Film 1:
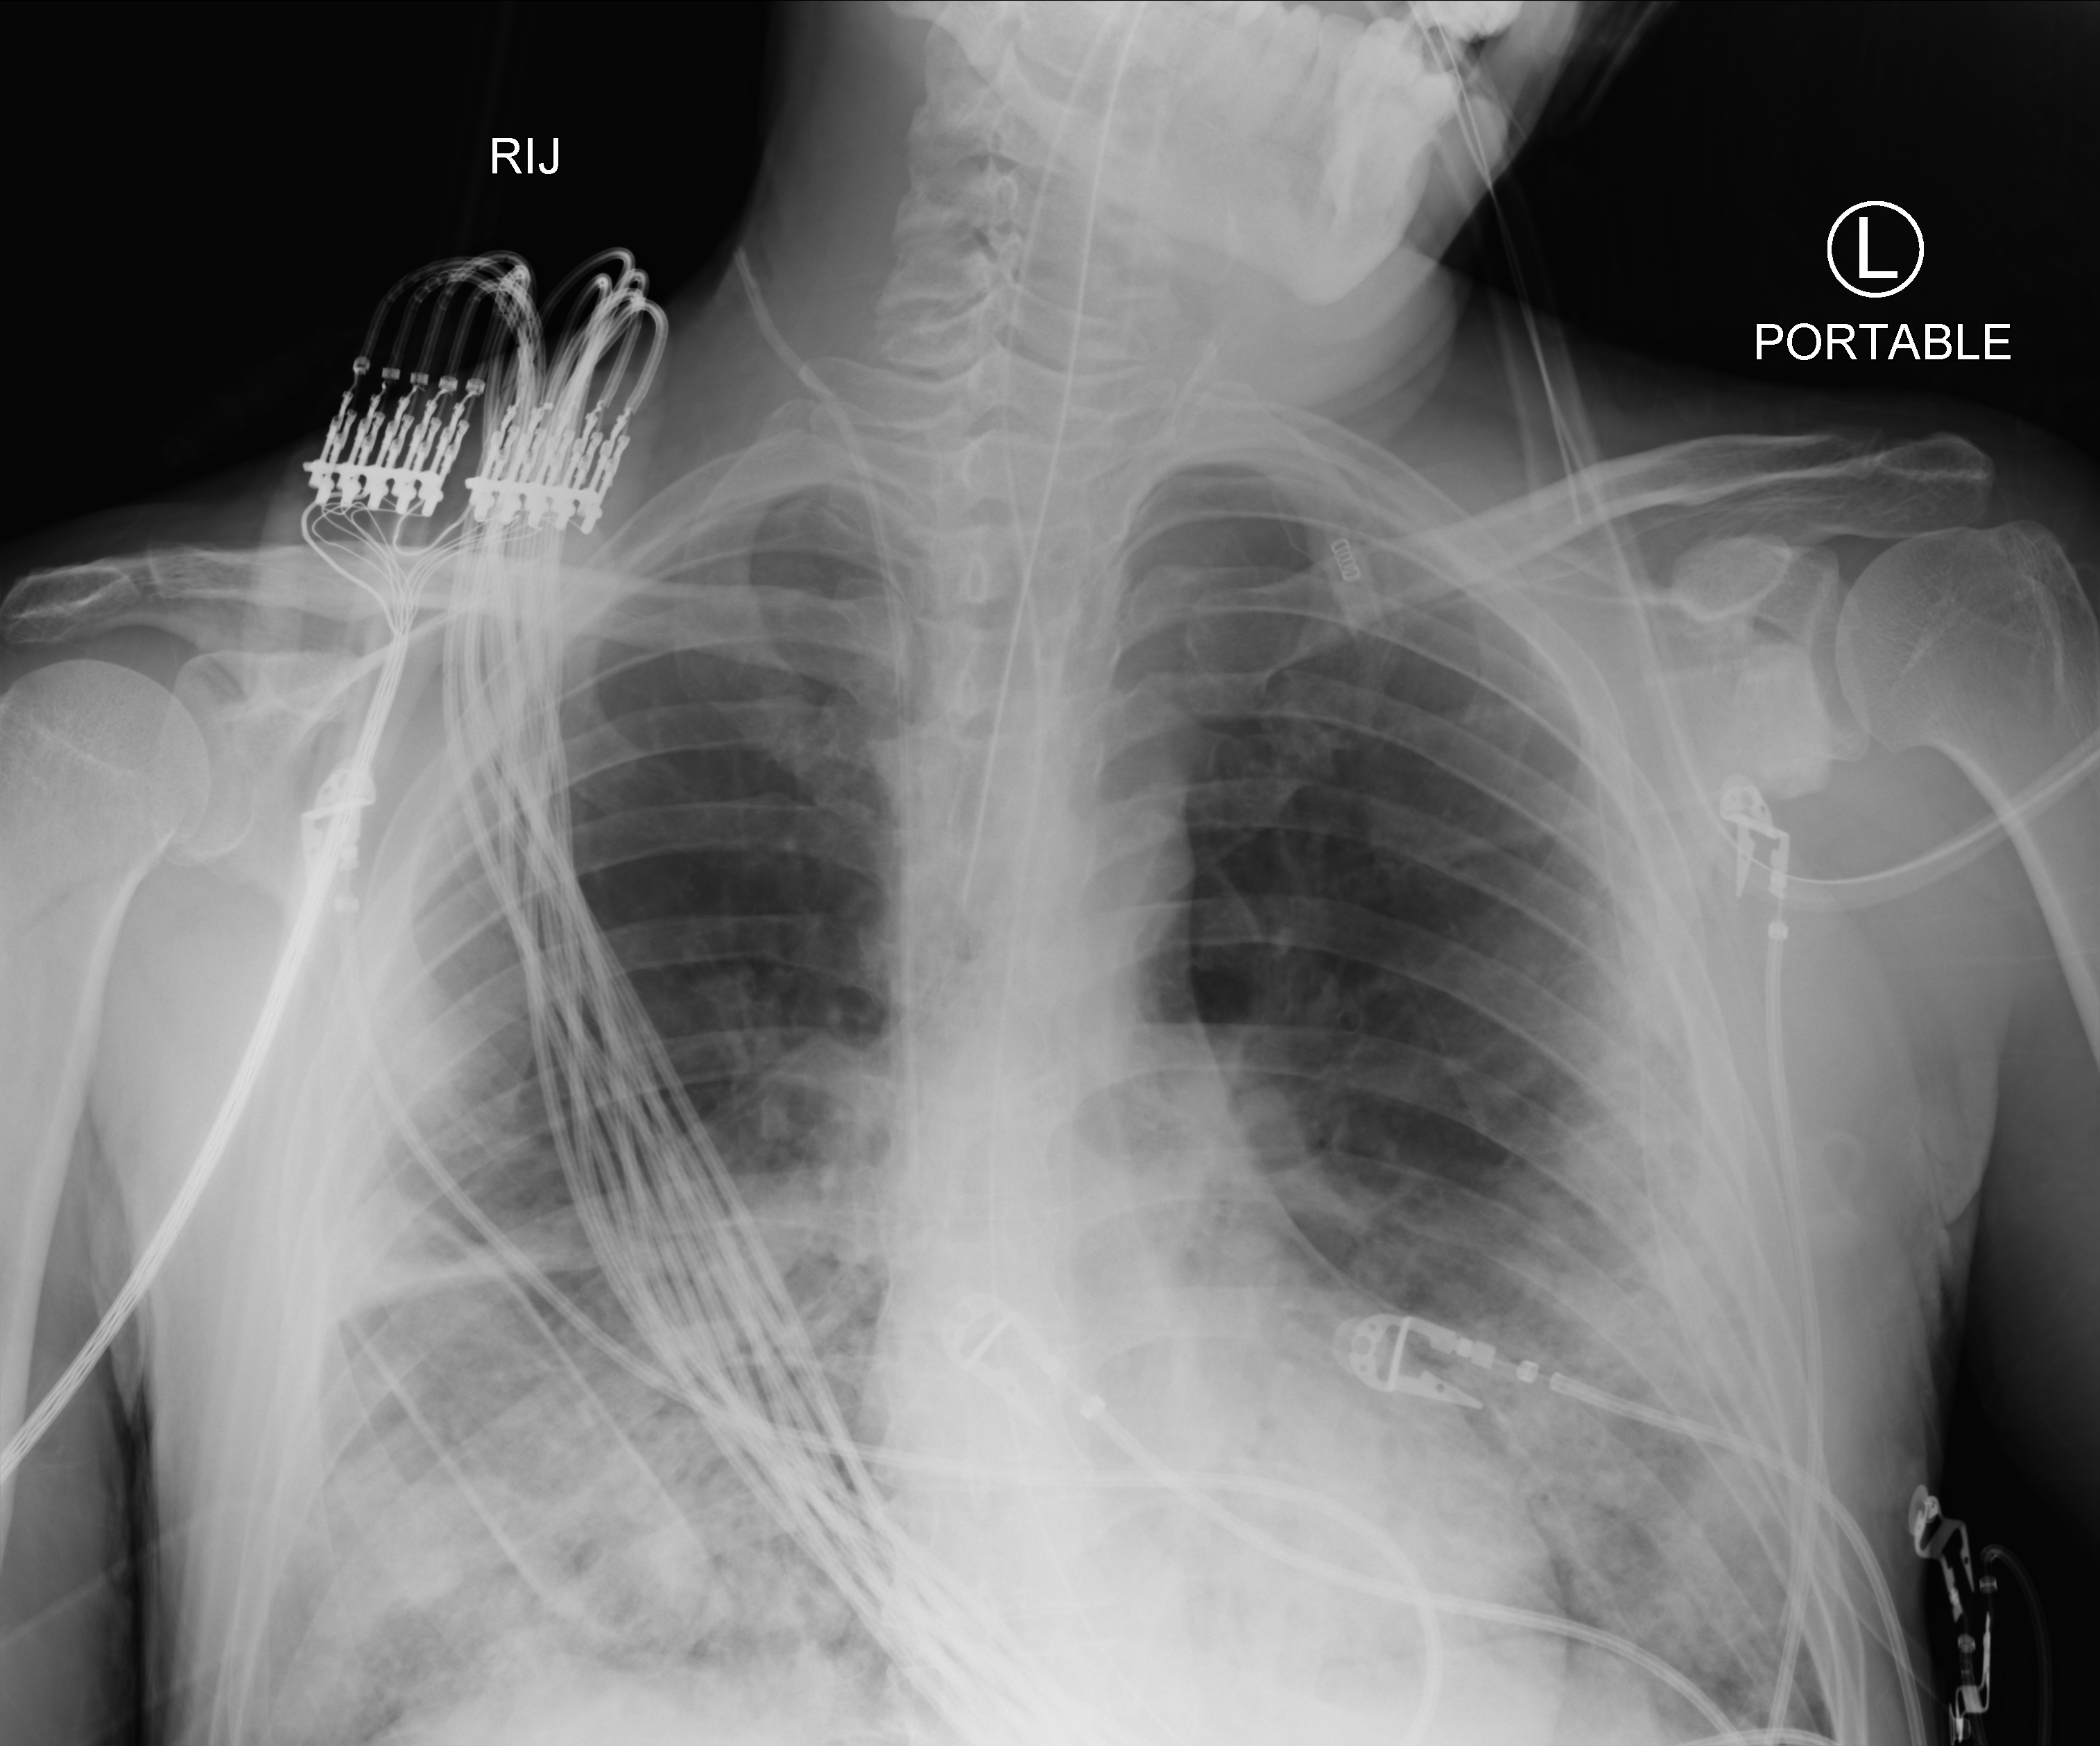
Frontal chest radiograph.
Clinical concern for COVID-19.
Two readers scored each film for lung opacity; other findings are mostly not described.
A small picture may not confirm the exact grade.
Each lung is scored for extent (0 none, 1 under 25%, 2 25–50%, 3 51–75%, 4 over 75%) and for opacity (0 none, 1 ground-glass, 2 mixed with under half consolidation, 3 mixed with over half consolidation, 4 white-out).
Reader 1: extent right 2, left 2 (total 4); opacity right 3, left 3 (total 6).
Reader 2: extent right 2, left 2 (total 4); opacity right 3, left 3 (total 6).
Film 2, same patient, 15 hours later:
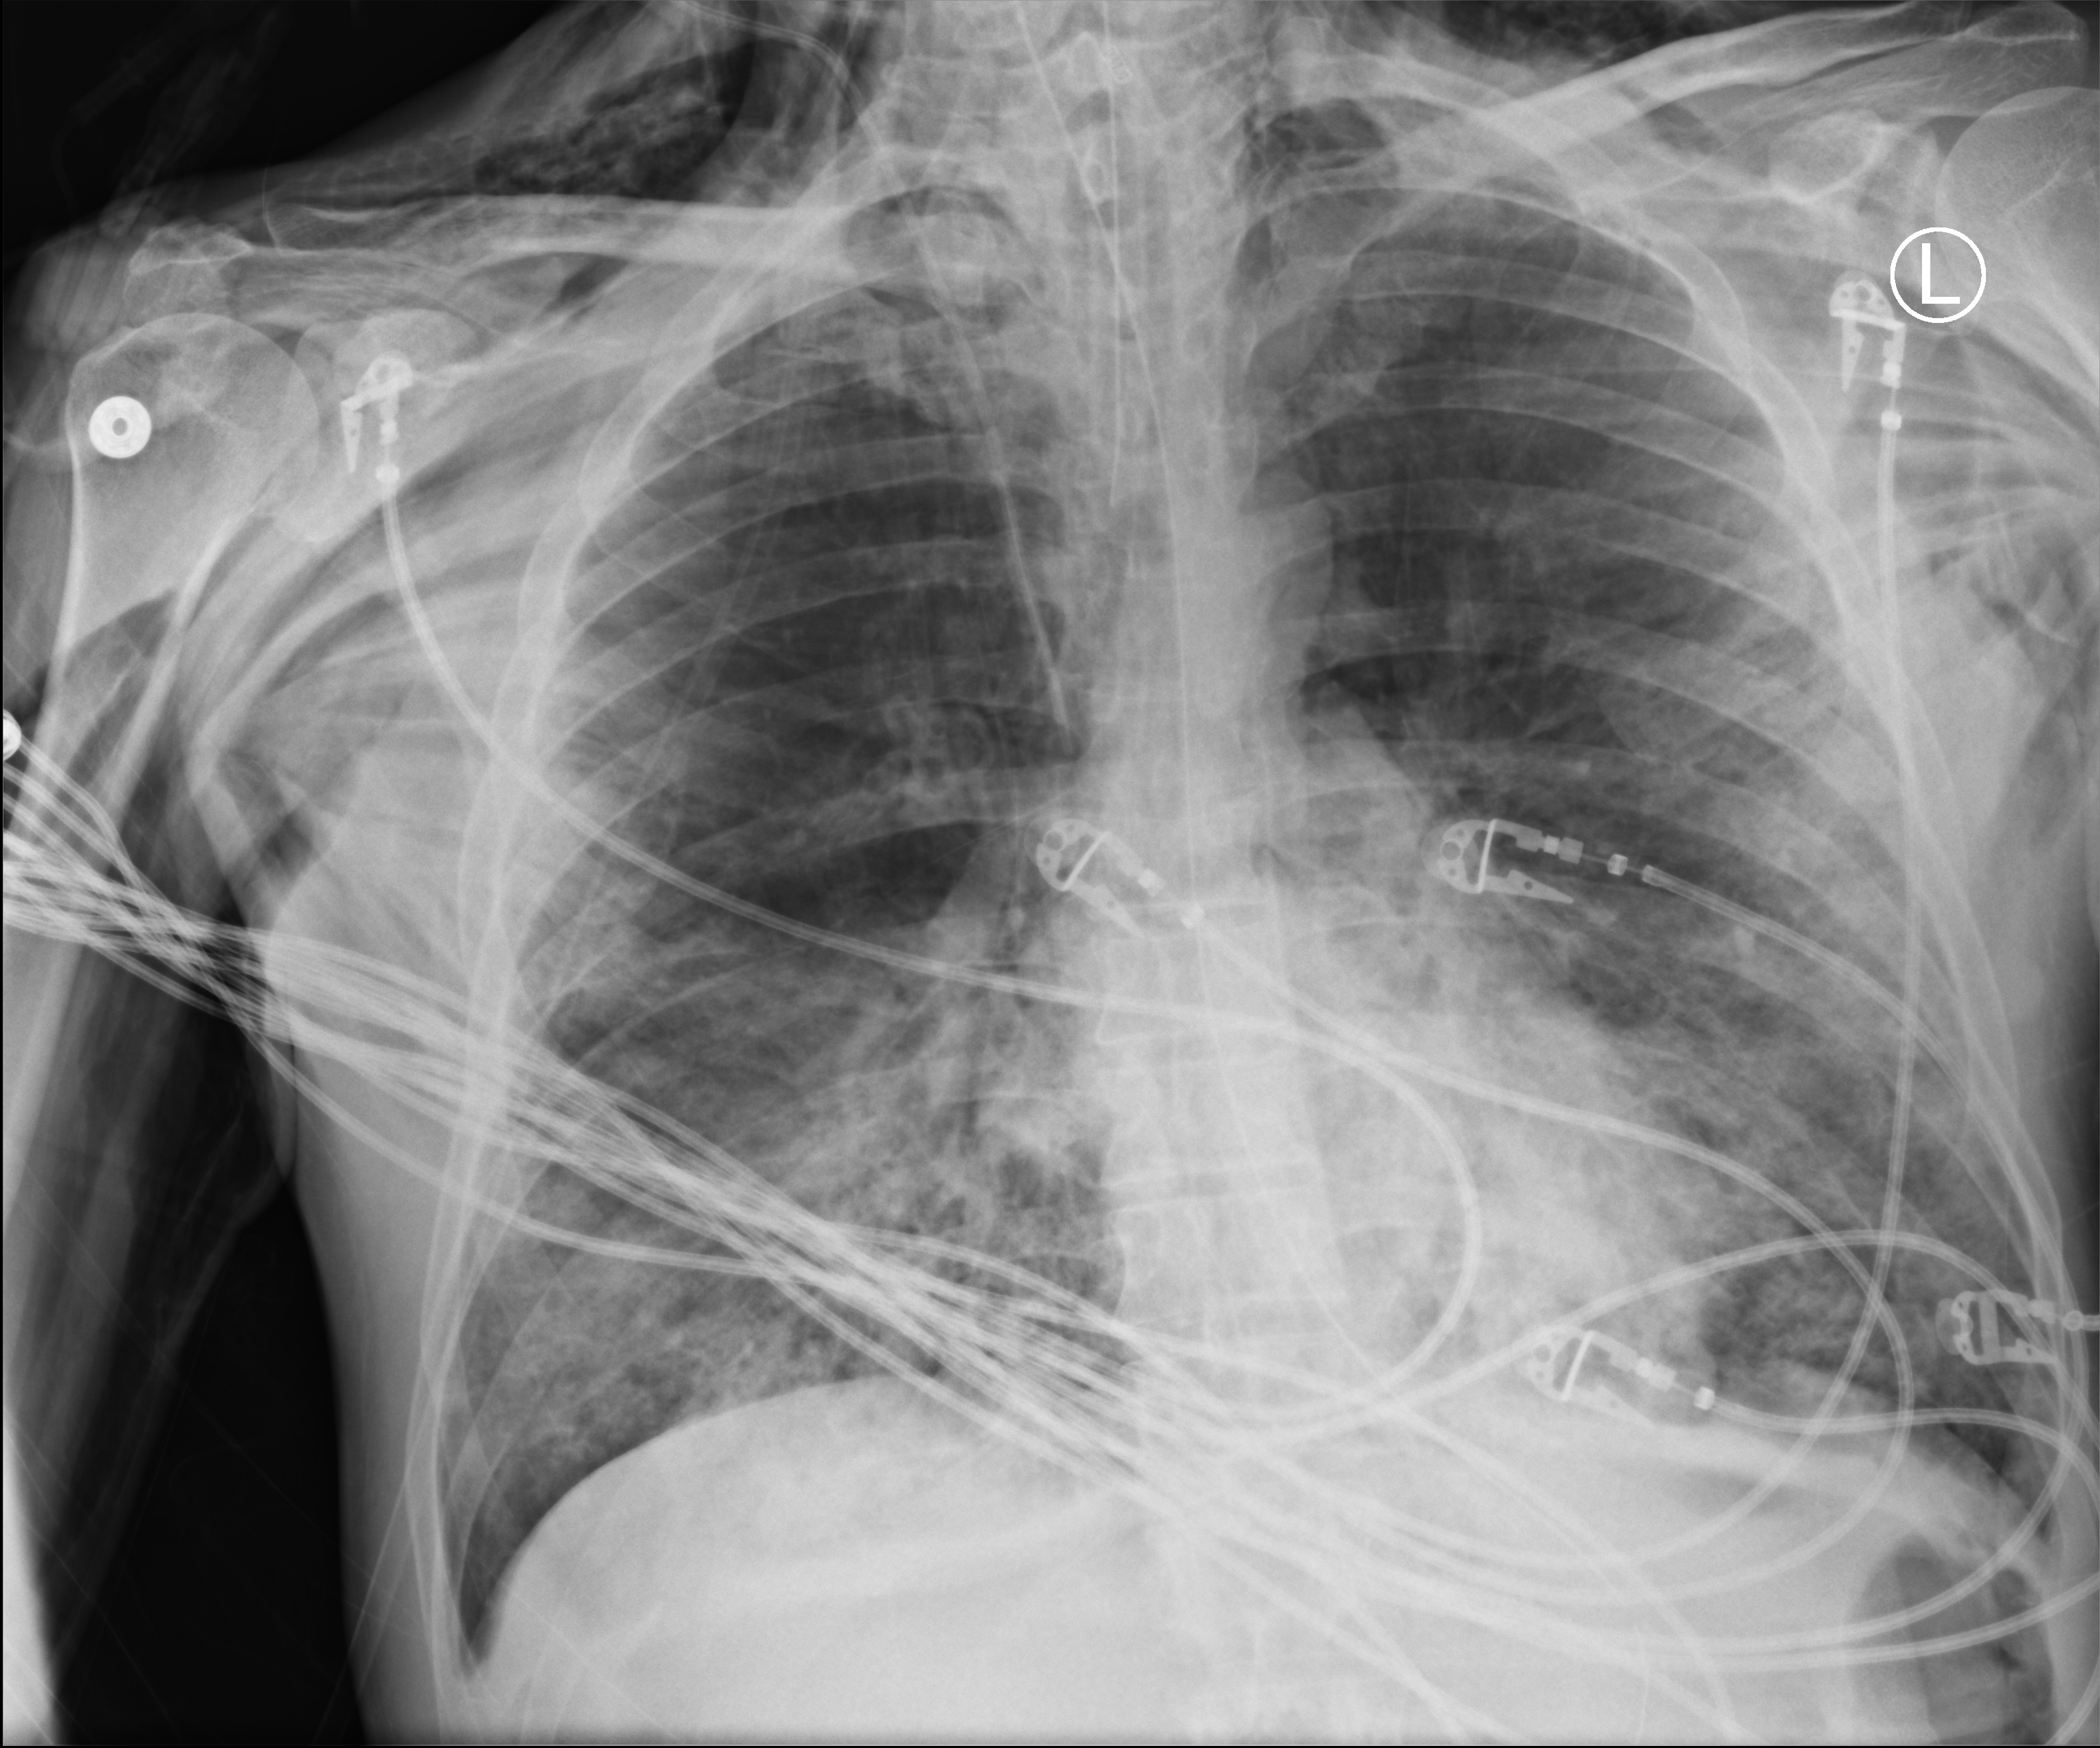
Reader 1: extent right 2, left 2 (total 4); opacity right 1, left 2 (total 3).
Reader 2: extent right 2, left 2 (total 4); opacity right 1, left 2 (total 3).
Mean total extent is 4 of 8 on both the first and the last film.